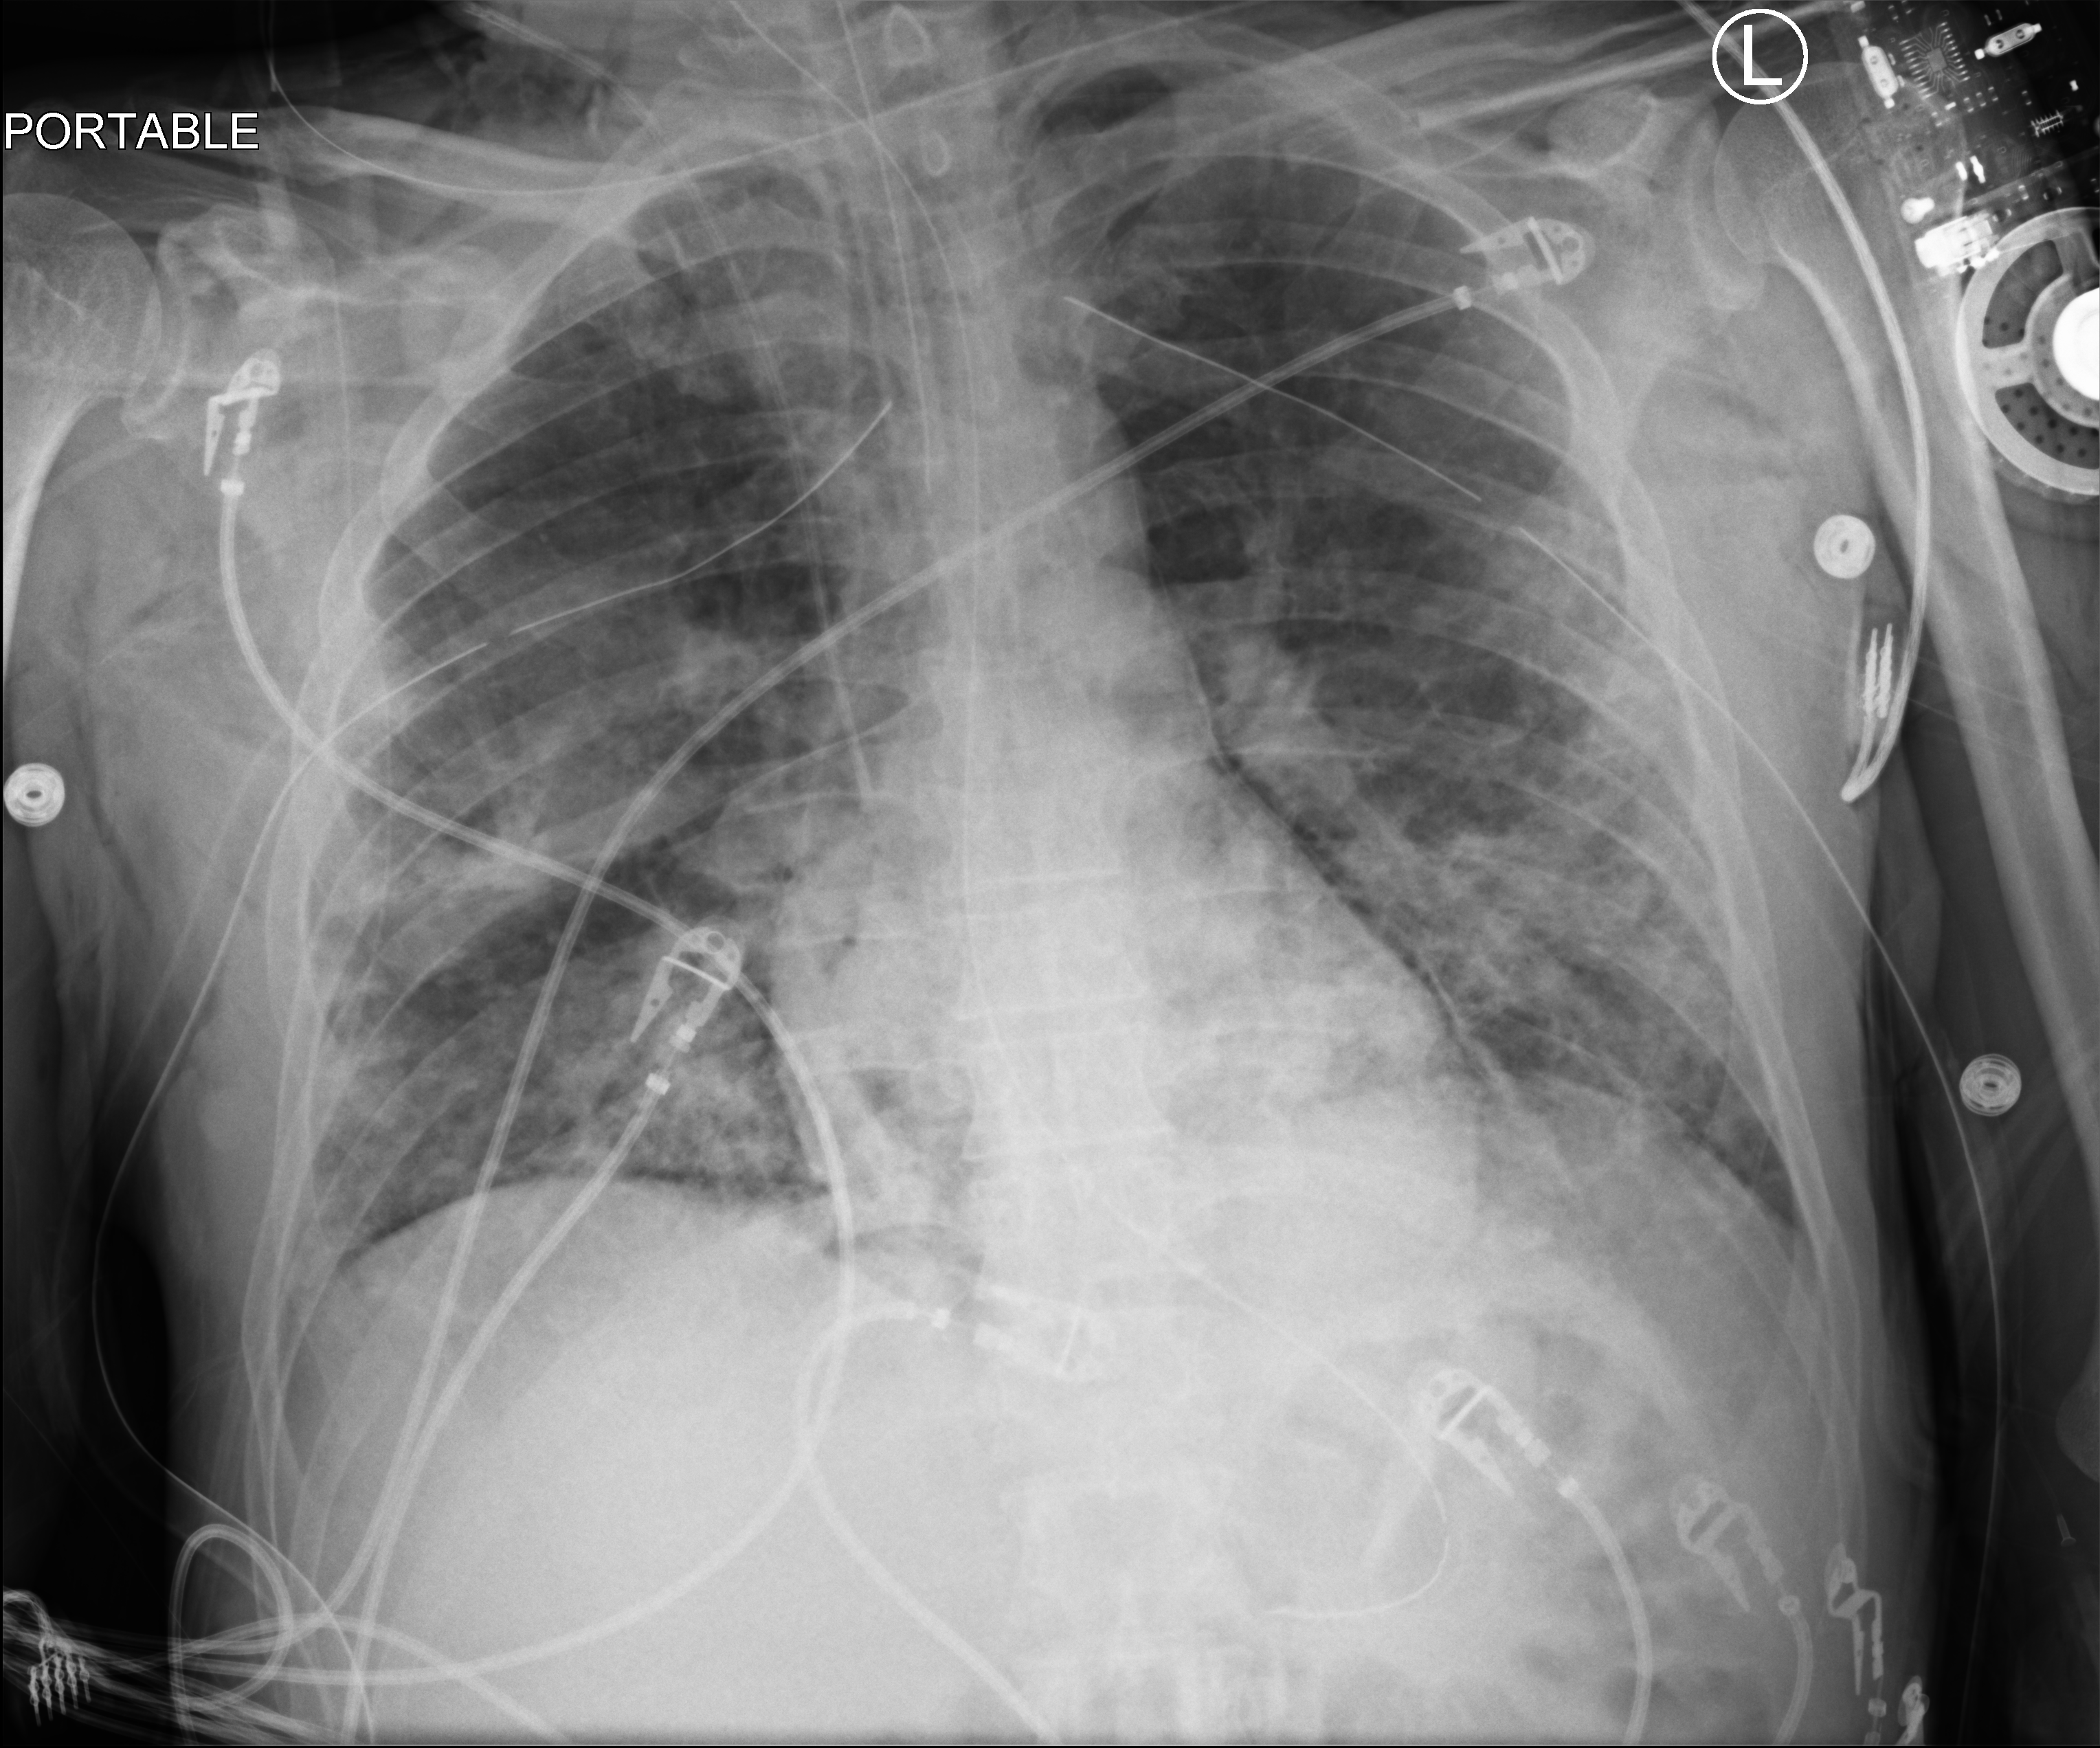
Frontal chest radiograph.
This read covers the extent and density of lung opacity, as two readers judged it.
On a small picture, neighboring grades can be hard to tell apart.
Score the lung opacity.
Right lung: one reader saw ground-glass opacity, involving 51–75%; the other saw mixed opacity, mostly ground-glass, involving 51–75%. Left lung: one reader saw ground-glass opacity, involving 51–75%; the other saw mixed opacity, mostly ground-glass, involving 51–75%.